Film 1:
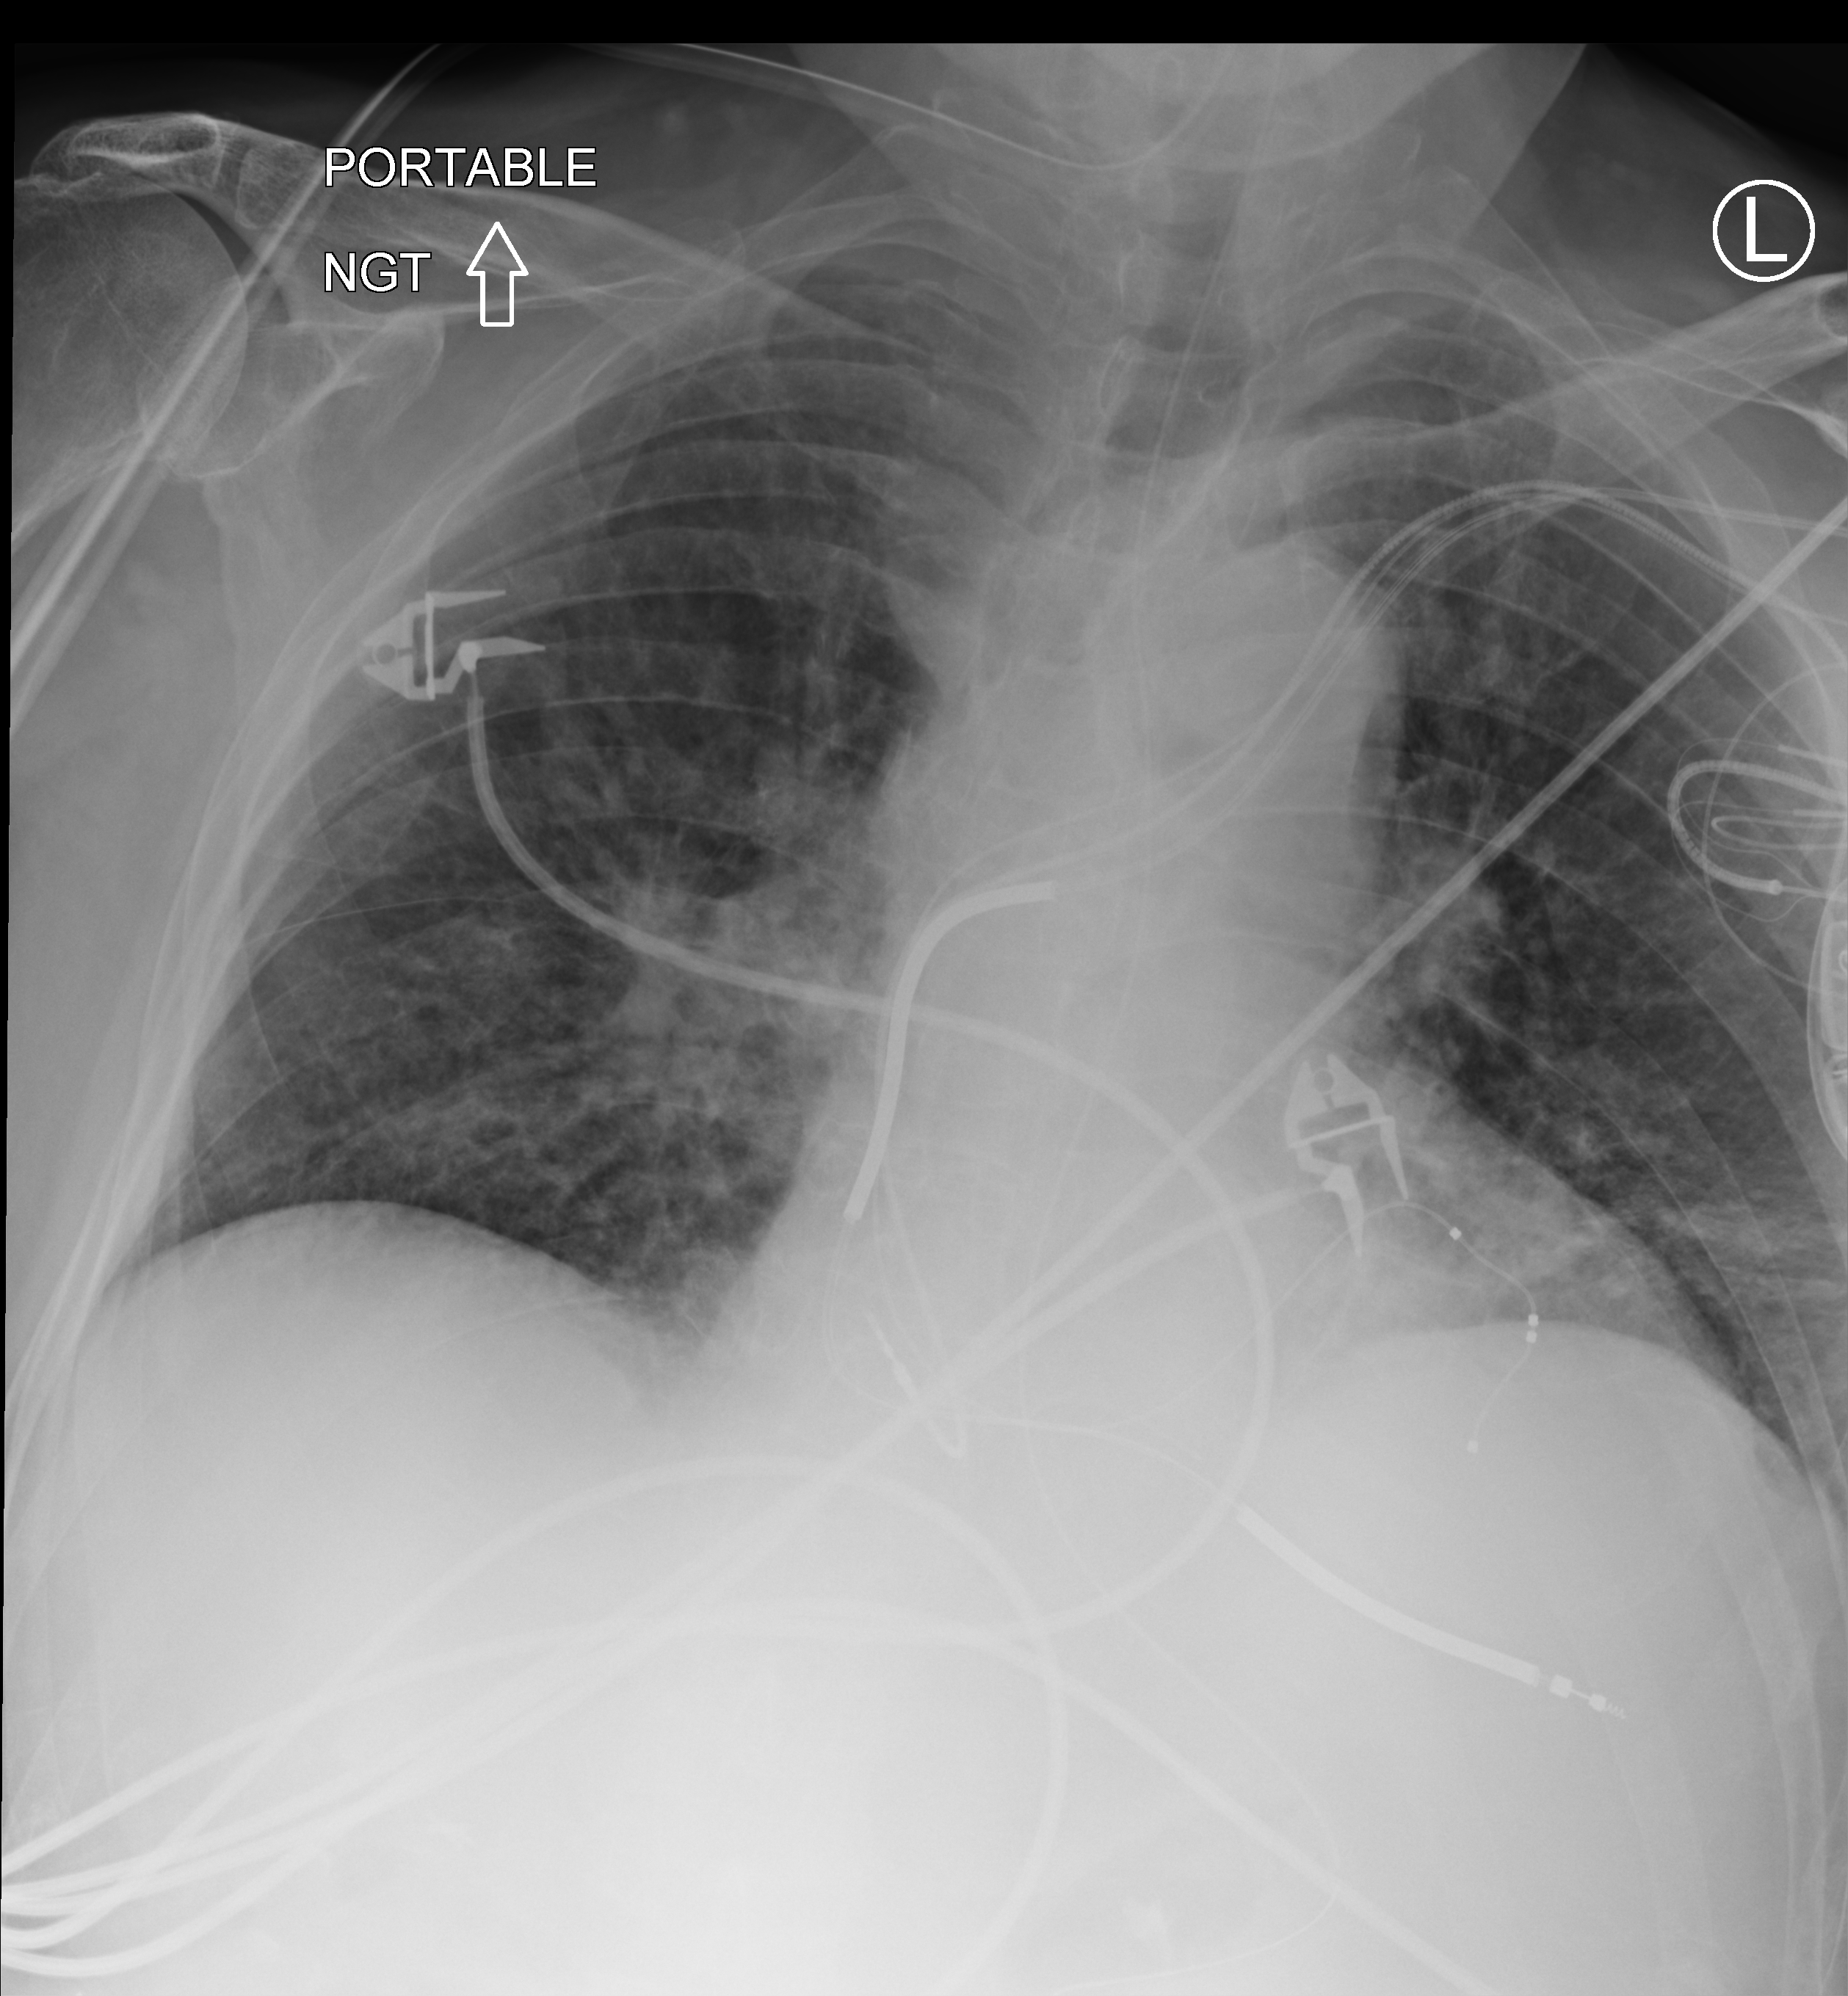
Chest X-ray, frontal view.
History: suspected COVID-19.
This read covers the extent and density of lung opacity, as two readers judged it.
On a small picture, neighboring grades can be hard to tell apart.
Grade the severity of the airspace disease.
Right lung: one reader saw ground-glass opacity, involving 25–50%; the other saw mixed opacity, mostly ground-glass, involving 25–50%. Left lung: mixed opacity, mostly ground-glass, involving up to 50% (readers differ).
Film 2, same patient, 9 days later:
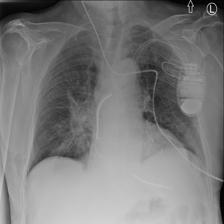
Right lung: one reader saw ground-glass opacity, involving under 25%; the other saw mixed opacity, mostly ground-glass, involving under 25%. Left lung: ground-glass opacity, involving under 25%.
Mean total extent fell from 3.5 of 8 on the first film to 2 on the last.